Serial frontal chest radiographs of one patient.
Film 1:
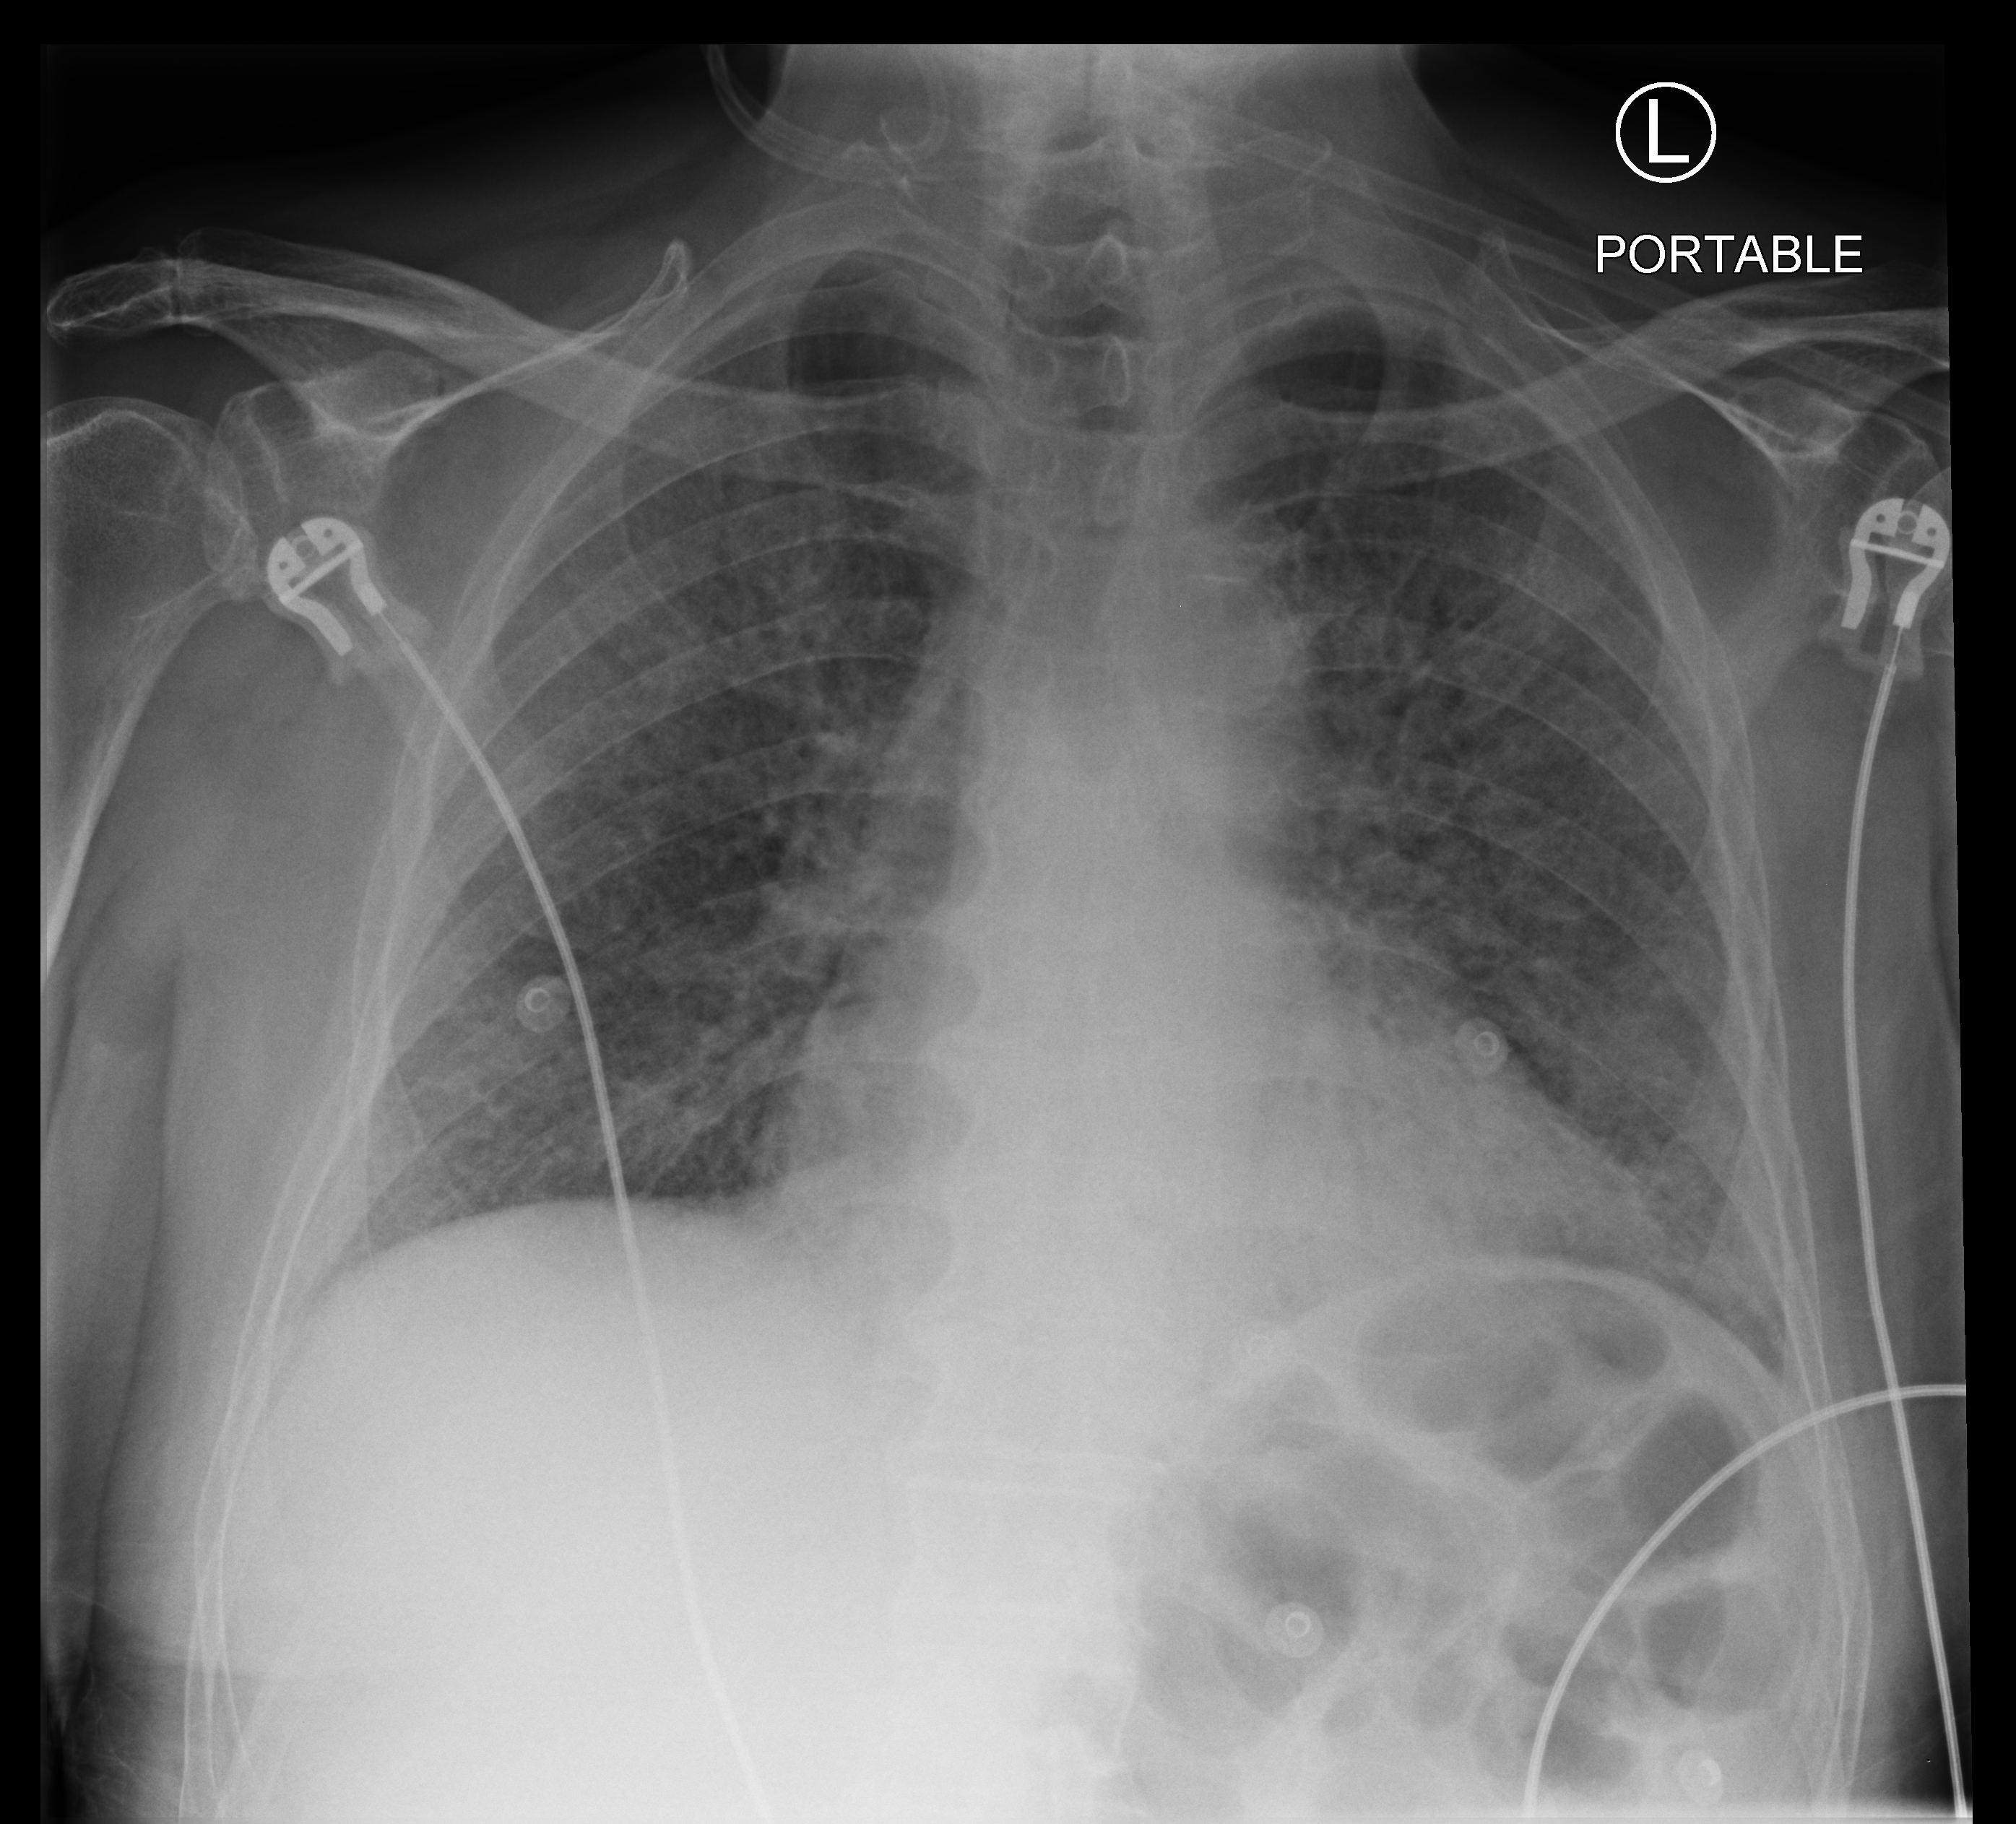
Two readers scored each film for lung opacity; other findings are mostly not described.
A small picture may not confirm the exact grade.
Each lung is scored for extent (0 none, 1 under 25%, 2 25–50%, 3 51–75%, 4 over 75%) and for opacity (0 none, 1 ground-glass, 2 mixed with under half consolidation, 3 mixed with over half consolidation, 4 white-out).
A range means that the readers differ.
Right lung extent 3–4, opacity 1–2; left lung extent 3–4, opacity 1–2. Mean totals: extent 7 of 8, opacity 3 of 8.
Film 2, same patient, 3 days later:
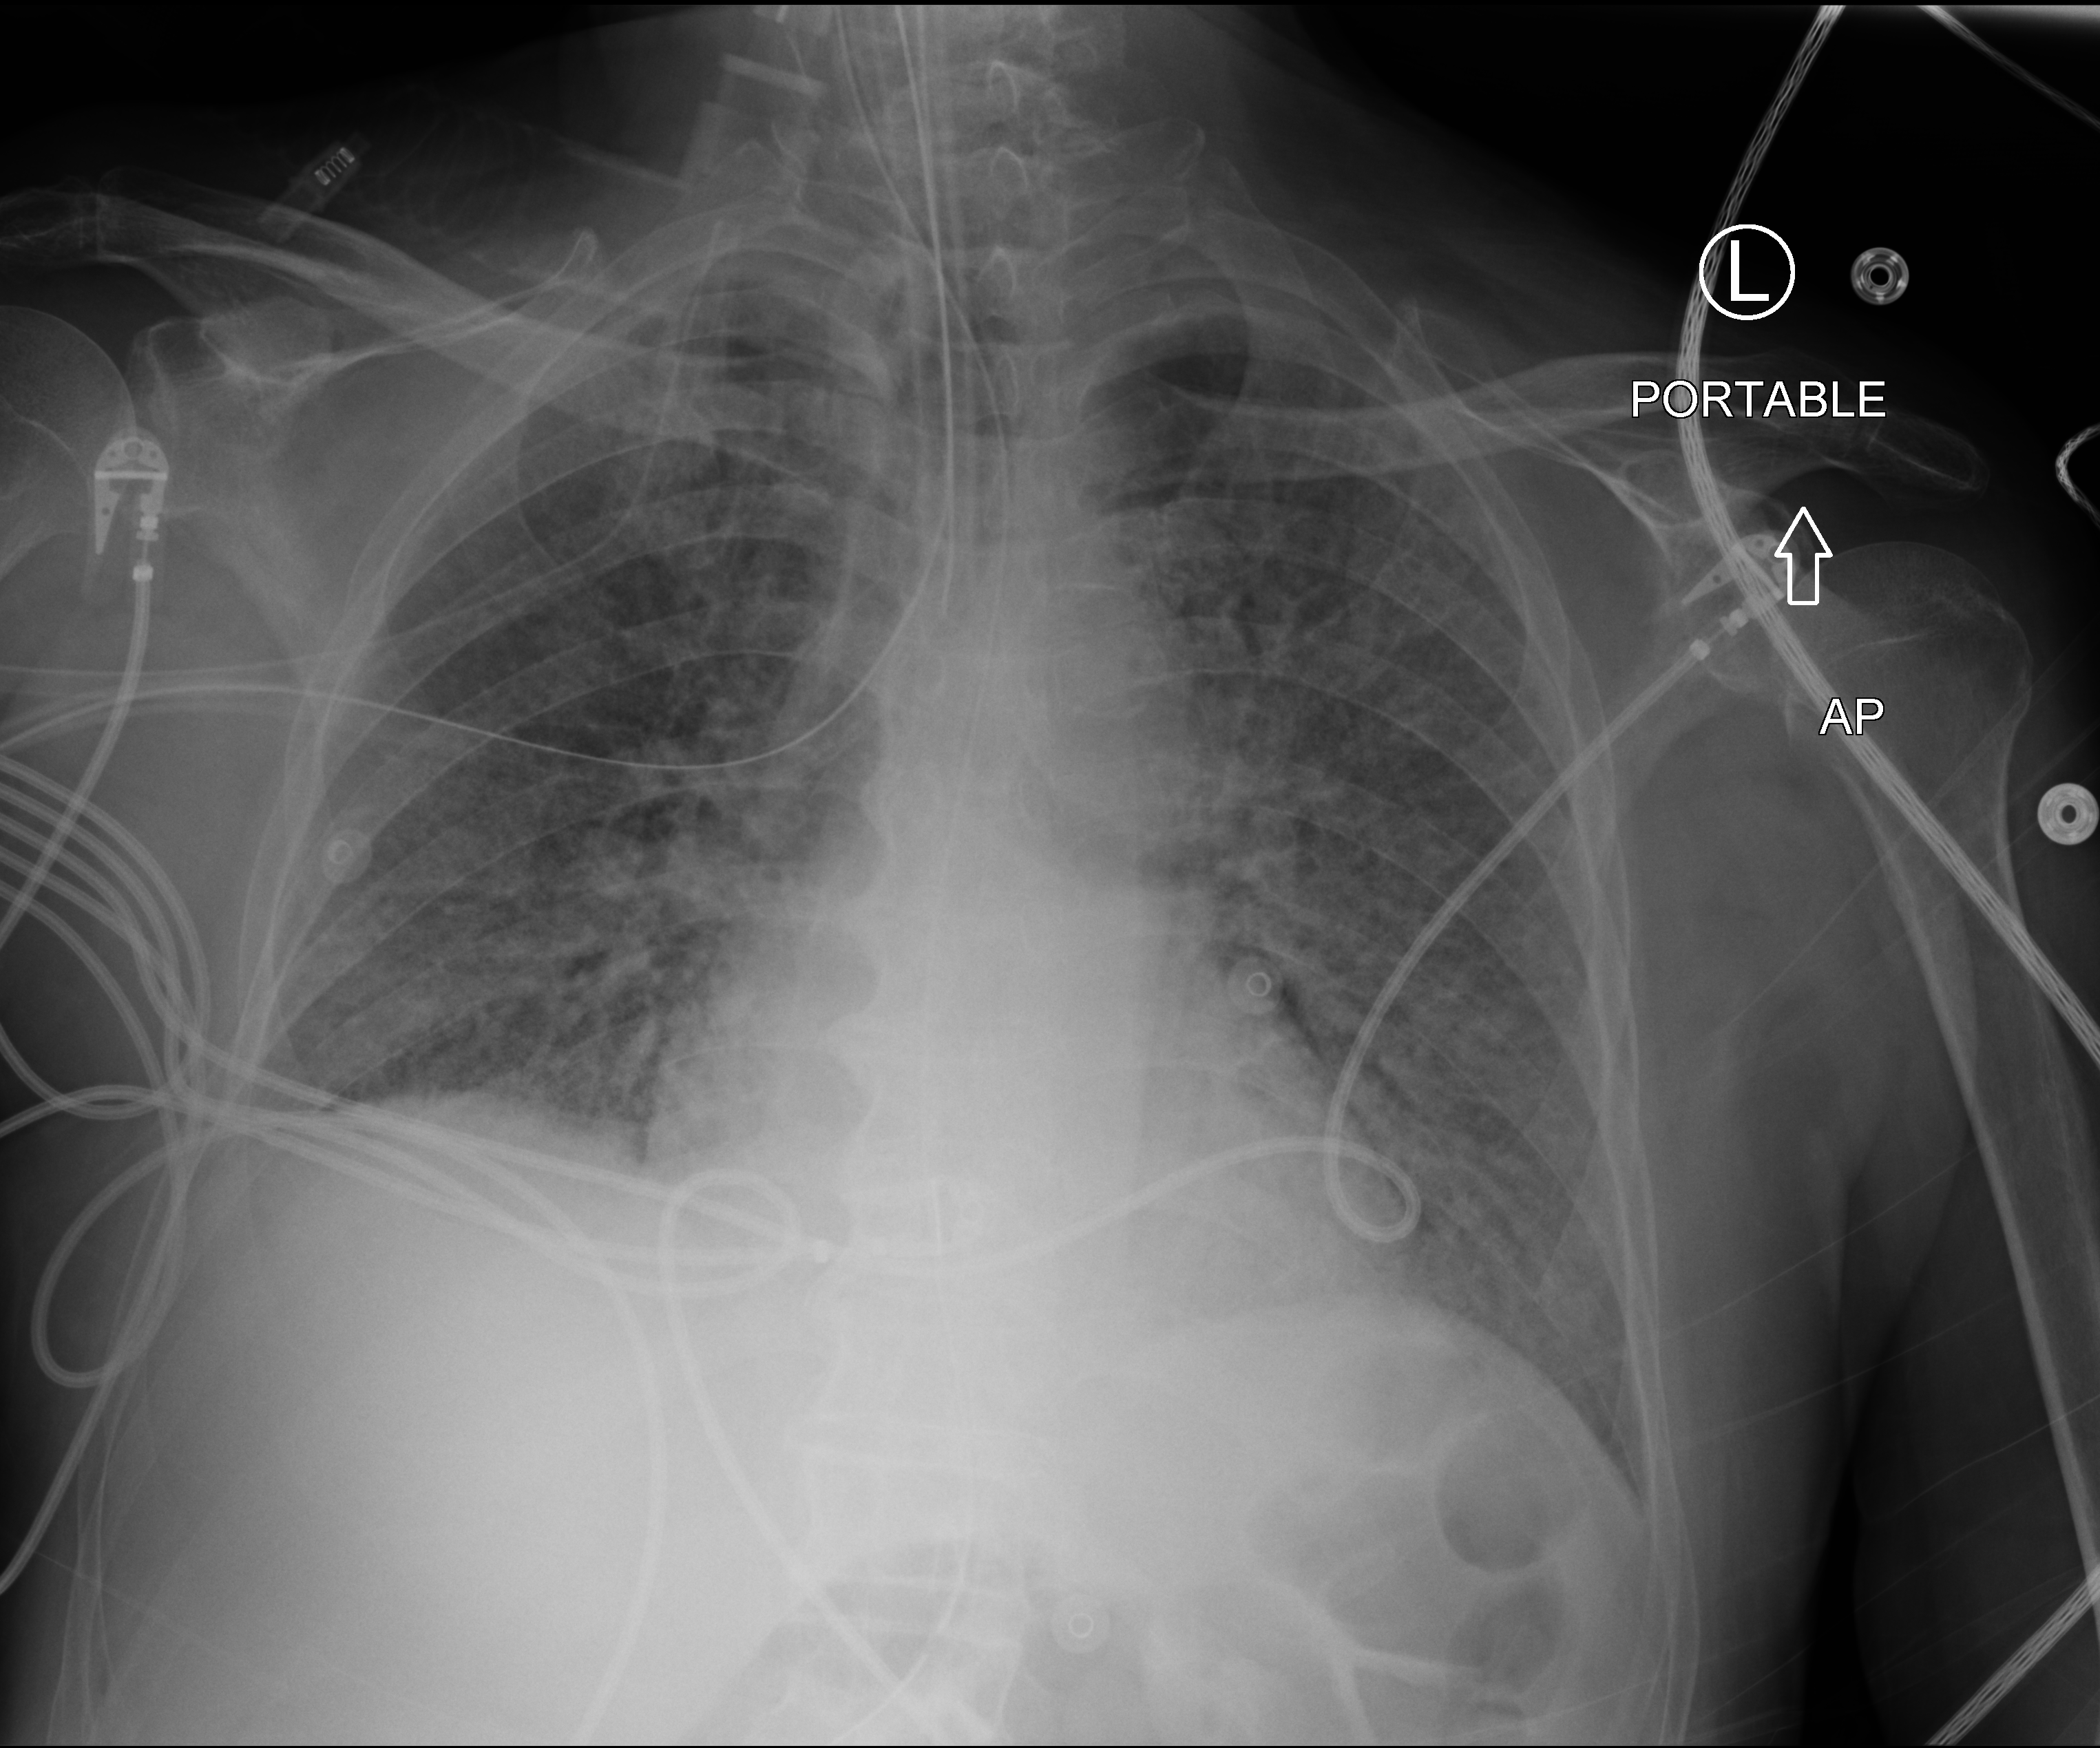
Right lung extent 4, opacity 1–2; left lung extent 4, opacity 1–2. Mean totals: extent 8 of 8, opacity 3 of 8.
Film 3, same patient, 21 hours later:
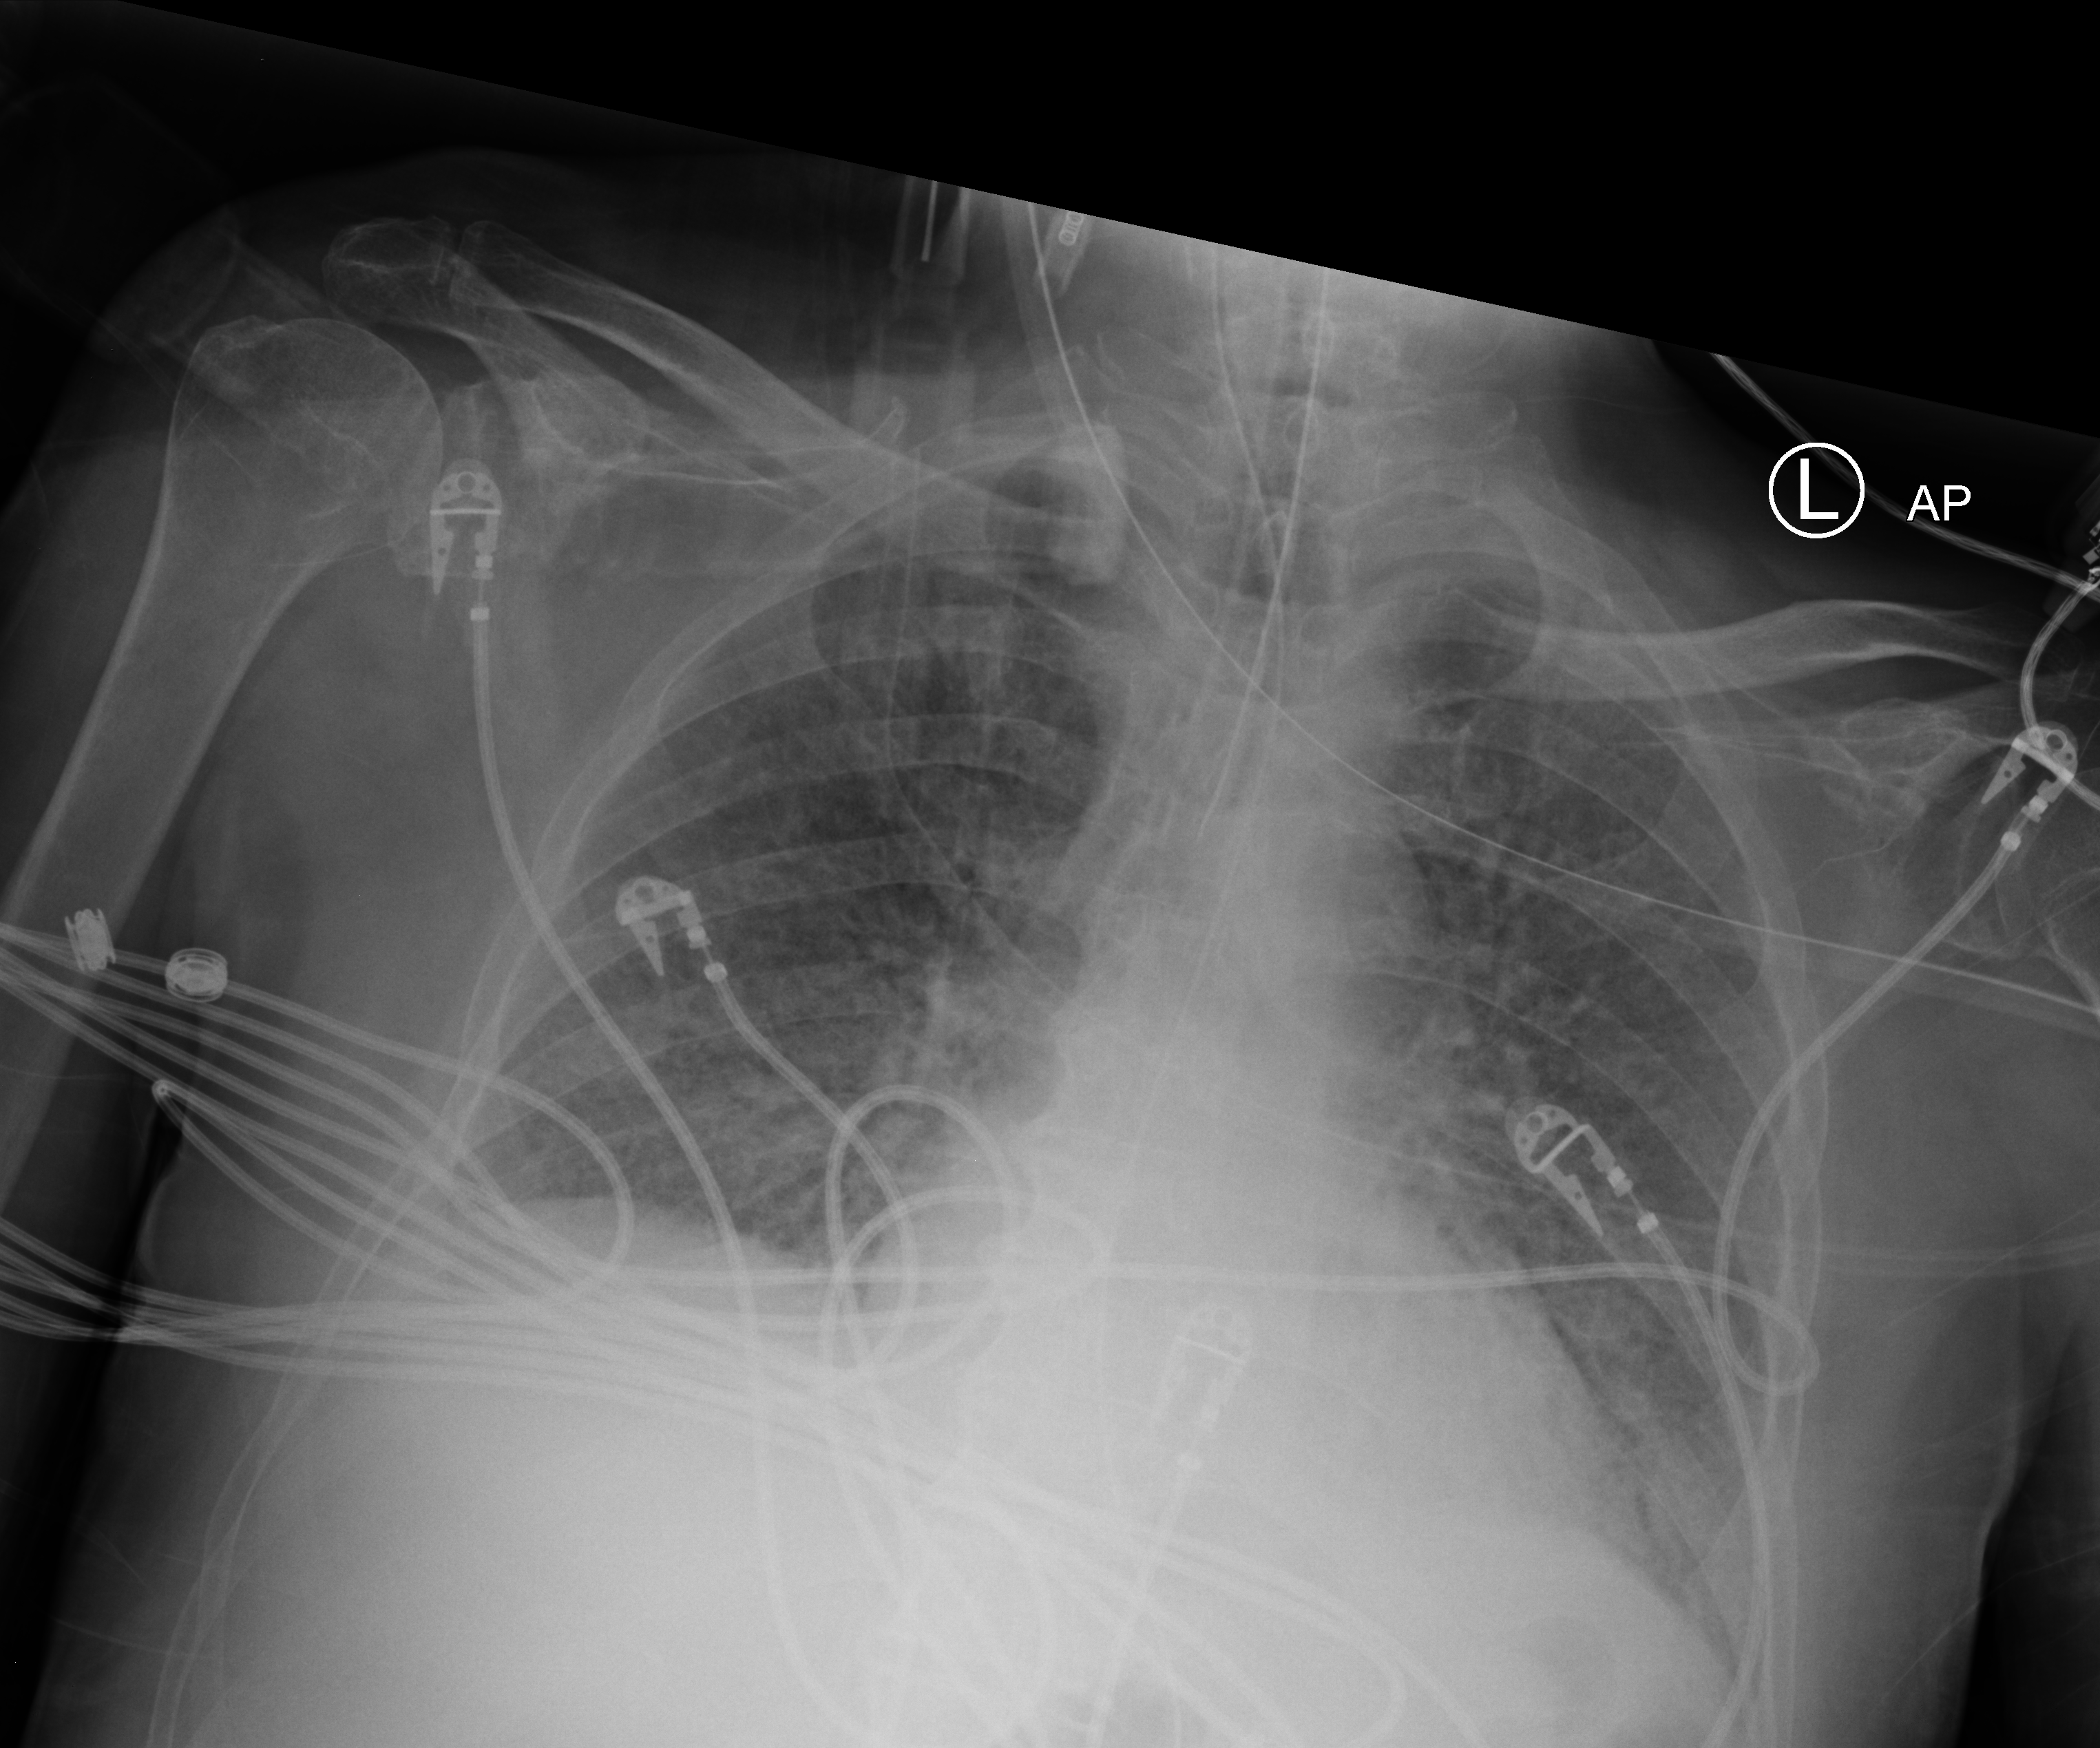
Right lung extent 4, opacity 1–2; left lung extent 4, opacity 1–2. Mean totals: extent 8 of 8, opacity 3 of 8.
From the first film to the last, mean total extent rose from 7 to 8 of 8.